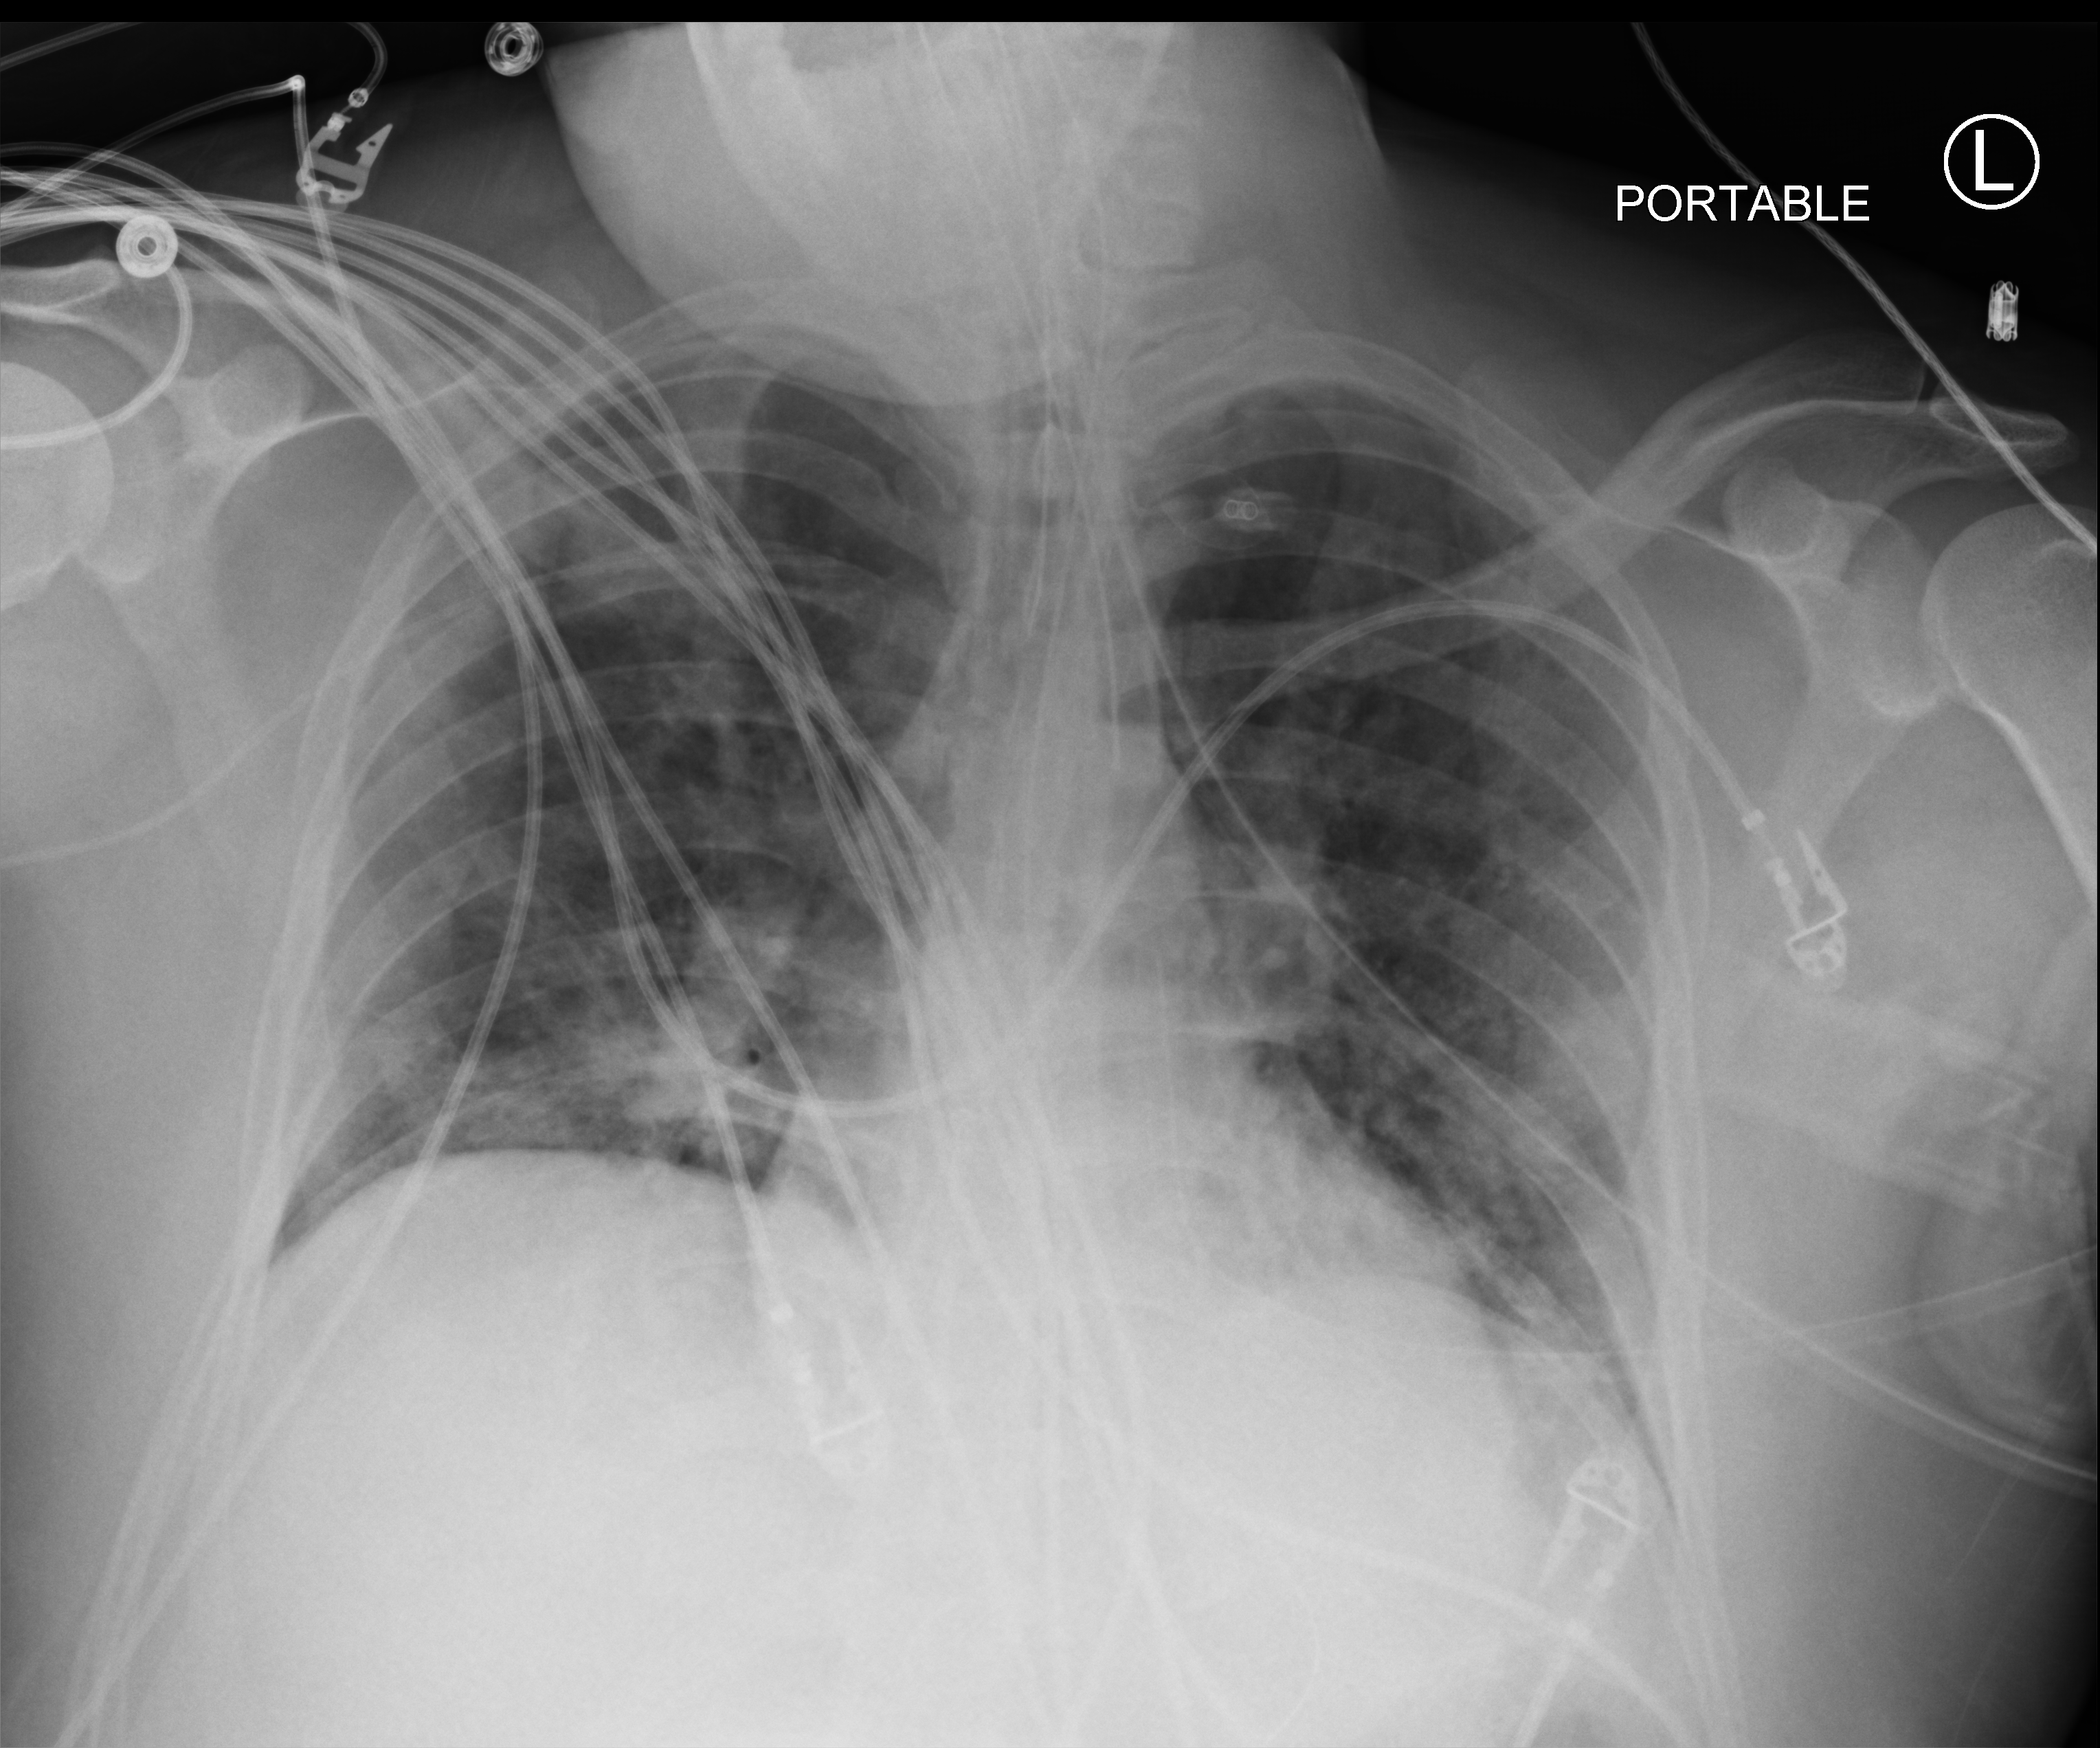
Chest X-ray, frontal view.
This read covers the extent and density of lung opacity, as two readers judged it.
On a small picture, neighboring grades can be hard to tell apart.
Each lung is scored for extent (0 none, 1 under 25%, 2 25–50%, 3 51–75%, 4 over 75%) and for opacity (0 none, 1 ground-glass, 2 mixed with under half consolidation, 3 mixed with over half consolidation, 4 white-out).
Reader 1: extent right 2, left 1 (total 3); opacity right 2, left 2 (total 4).
Reader 2: extent right 1, left 1 (total 2); opacity right 1, left 1 (total 2).